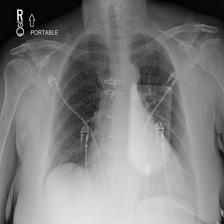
Frontal chest film.
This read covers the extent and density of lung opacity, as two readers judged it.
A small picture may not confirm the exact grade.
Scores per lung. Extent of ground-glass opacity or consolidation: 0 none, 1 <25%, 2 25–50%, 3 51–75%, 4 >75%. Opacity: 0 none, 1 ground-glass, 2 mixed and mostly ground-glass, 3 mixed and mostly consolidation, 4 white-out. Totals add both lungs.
{"reads": [{"right_extent": 0, "right_opacity": 0, "left_extent": 0, "left_opacity": 0}, {"right_extent": 0, "right_opacity": 0, "left_extent": 0, "left_opacity": 0}]}